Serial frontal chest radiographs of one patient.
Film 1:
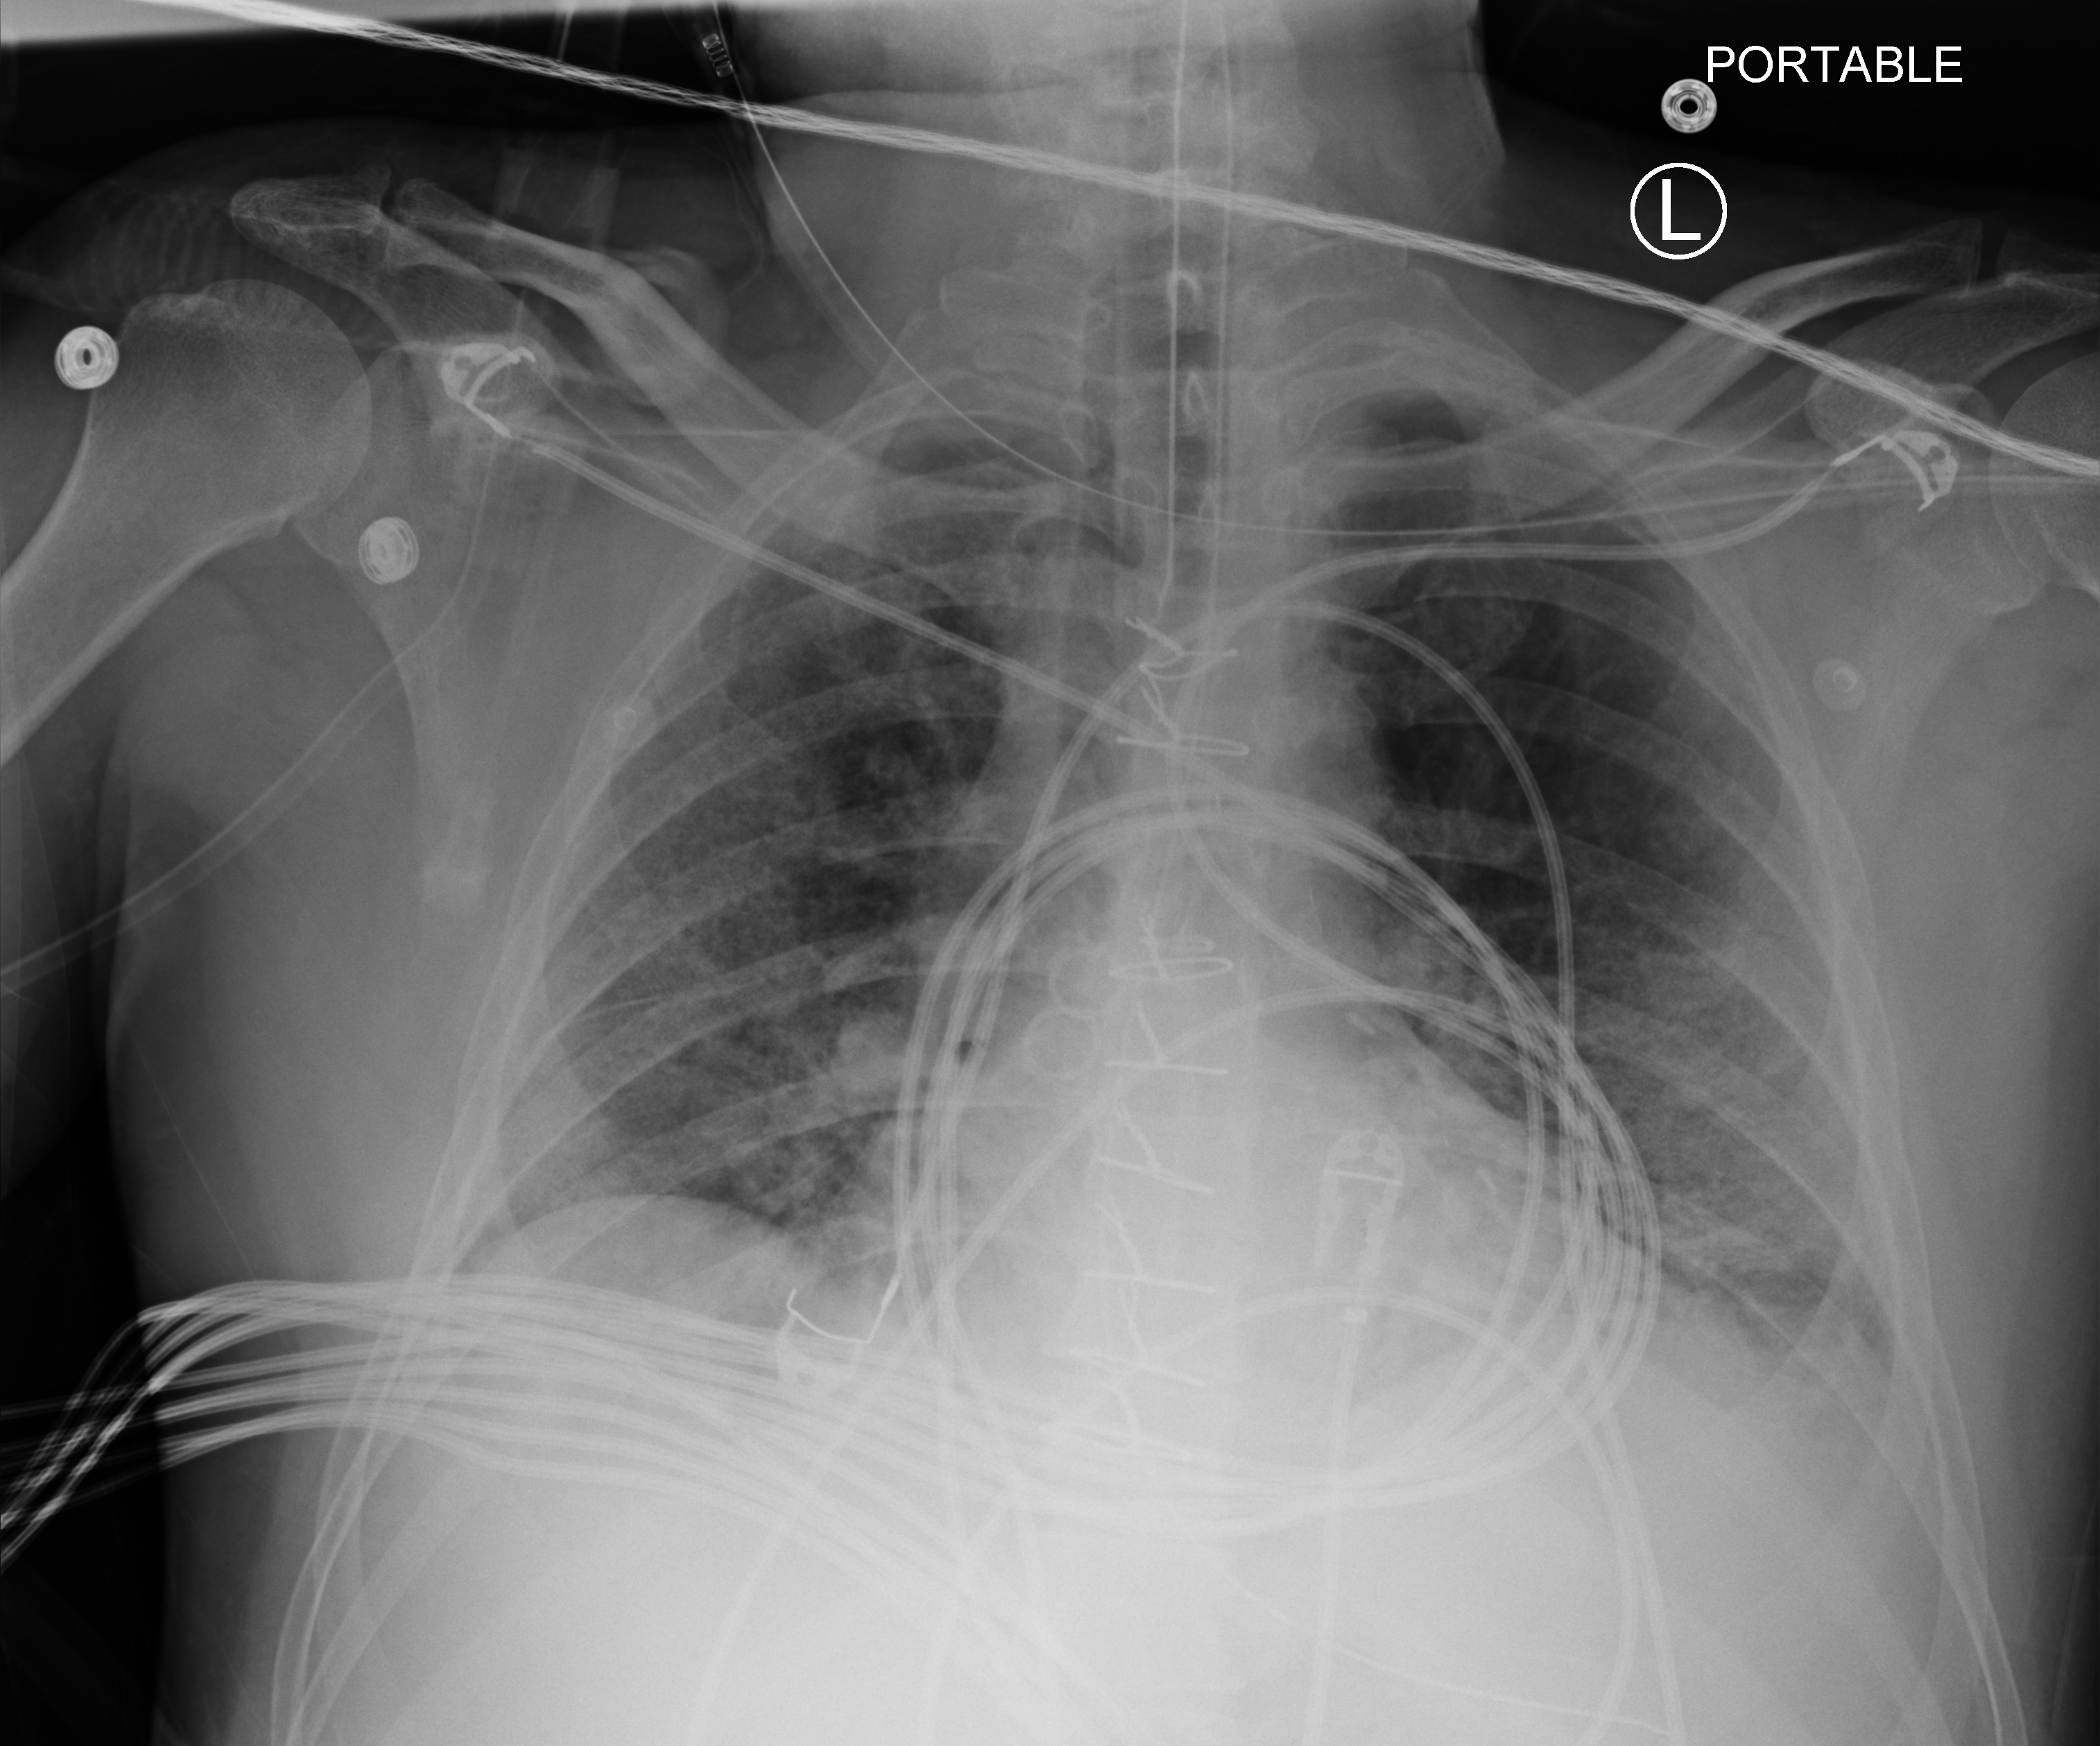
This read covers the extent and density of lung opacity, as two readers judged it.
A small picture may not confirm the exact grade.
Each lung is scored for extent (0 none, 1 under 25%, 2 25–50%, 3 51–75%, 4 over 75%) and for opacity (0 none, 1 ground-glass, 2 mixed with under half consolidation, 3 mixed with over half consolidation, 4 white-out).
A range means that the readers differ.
Right lung extent 2, opacity 1; left lung extent 2, opacity 1. Mean totals: extent 4 of 8, opacity 2 of 8.
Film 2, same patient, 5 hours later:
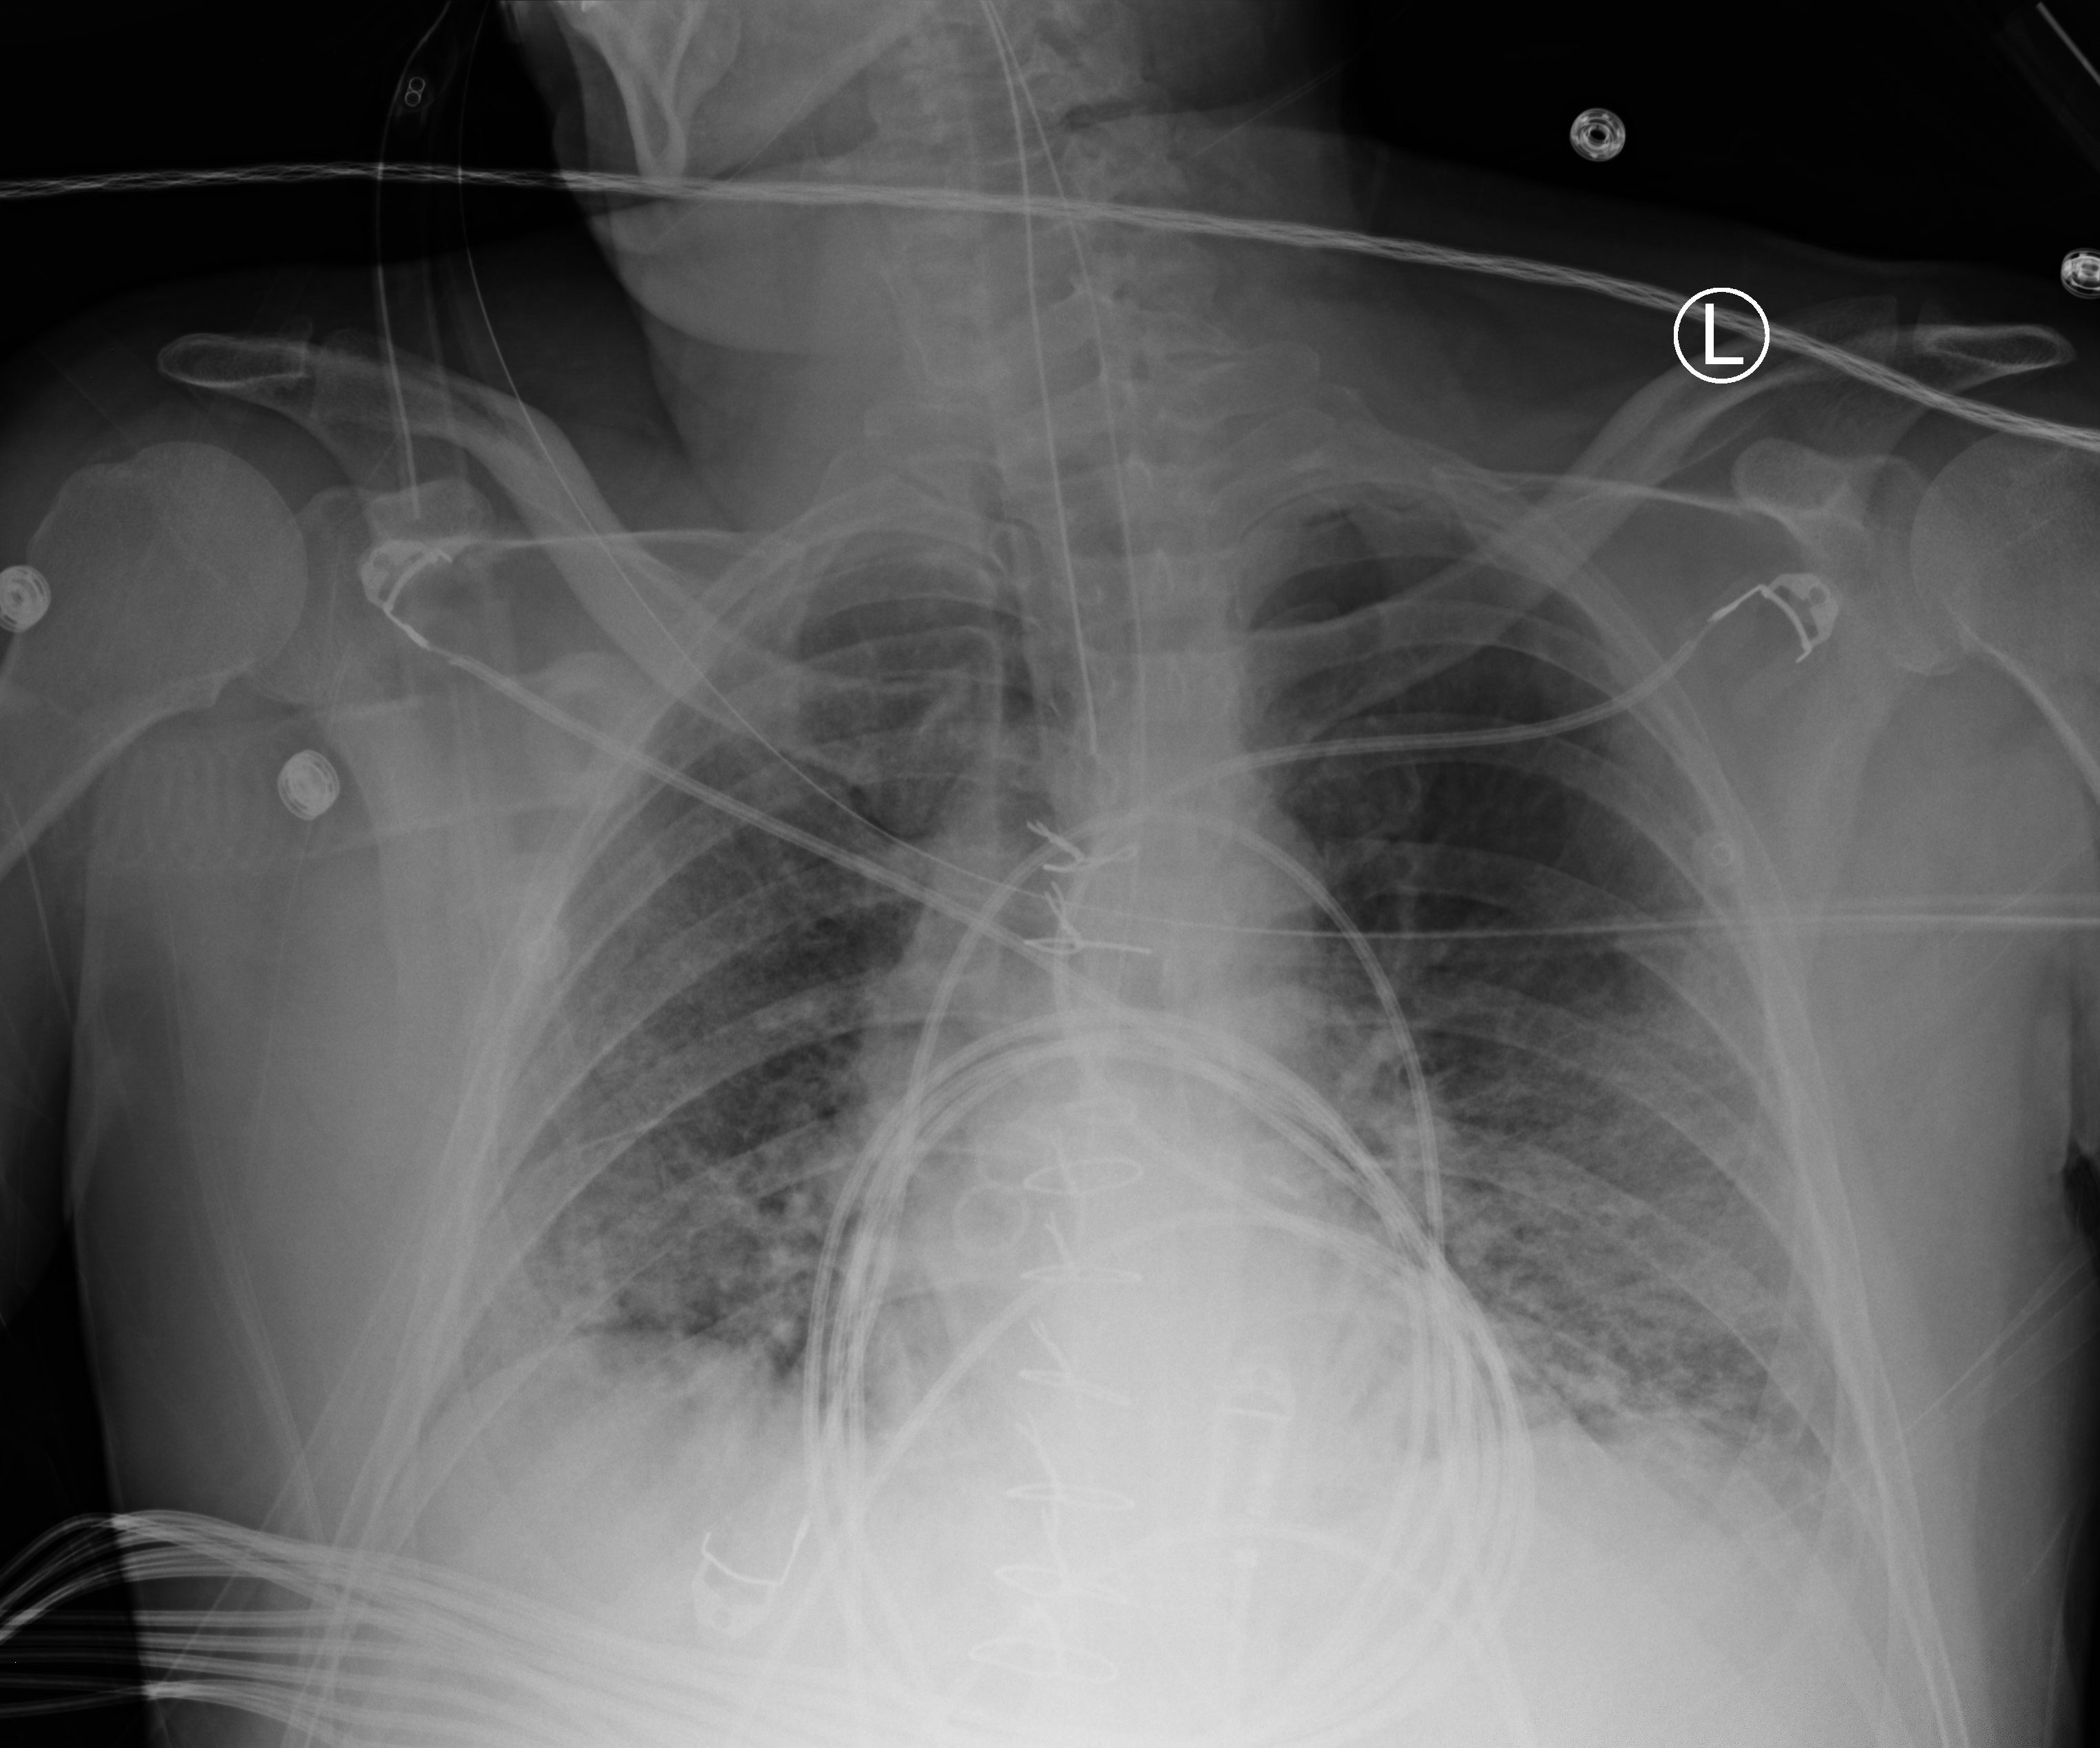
Right lung extent 2–4, opacity 1; left lung extent 2, opacity 1–2. Mean totals: extent 5 of 8, opacity 2.5 of 8.
From the first film to the last, mean total extent rose from 4 to 5 of 8.